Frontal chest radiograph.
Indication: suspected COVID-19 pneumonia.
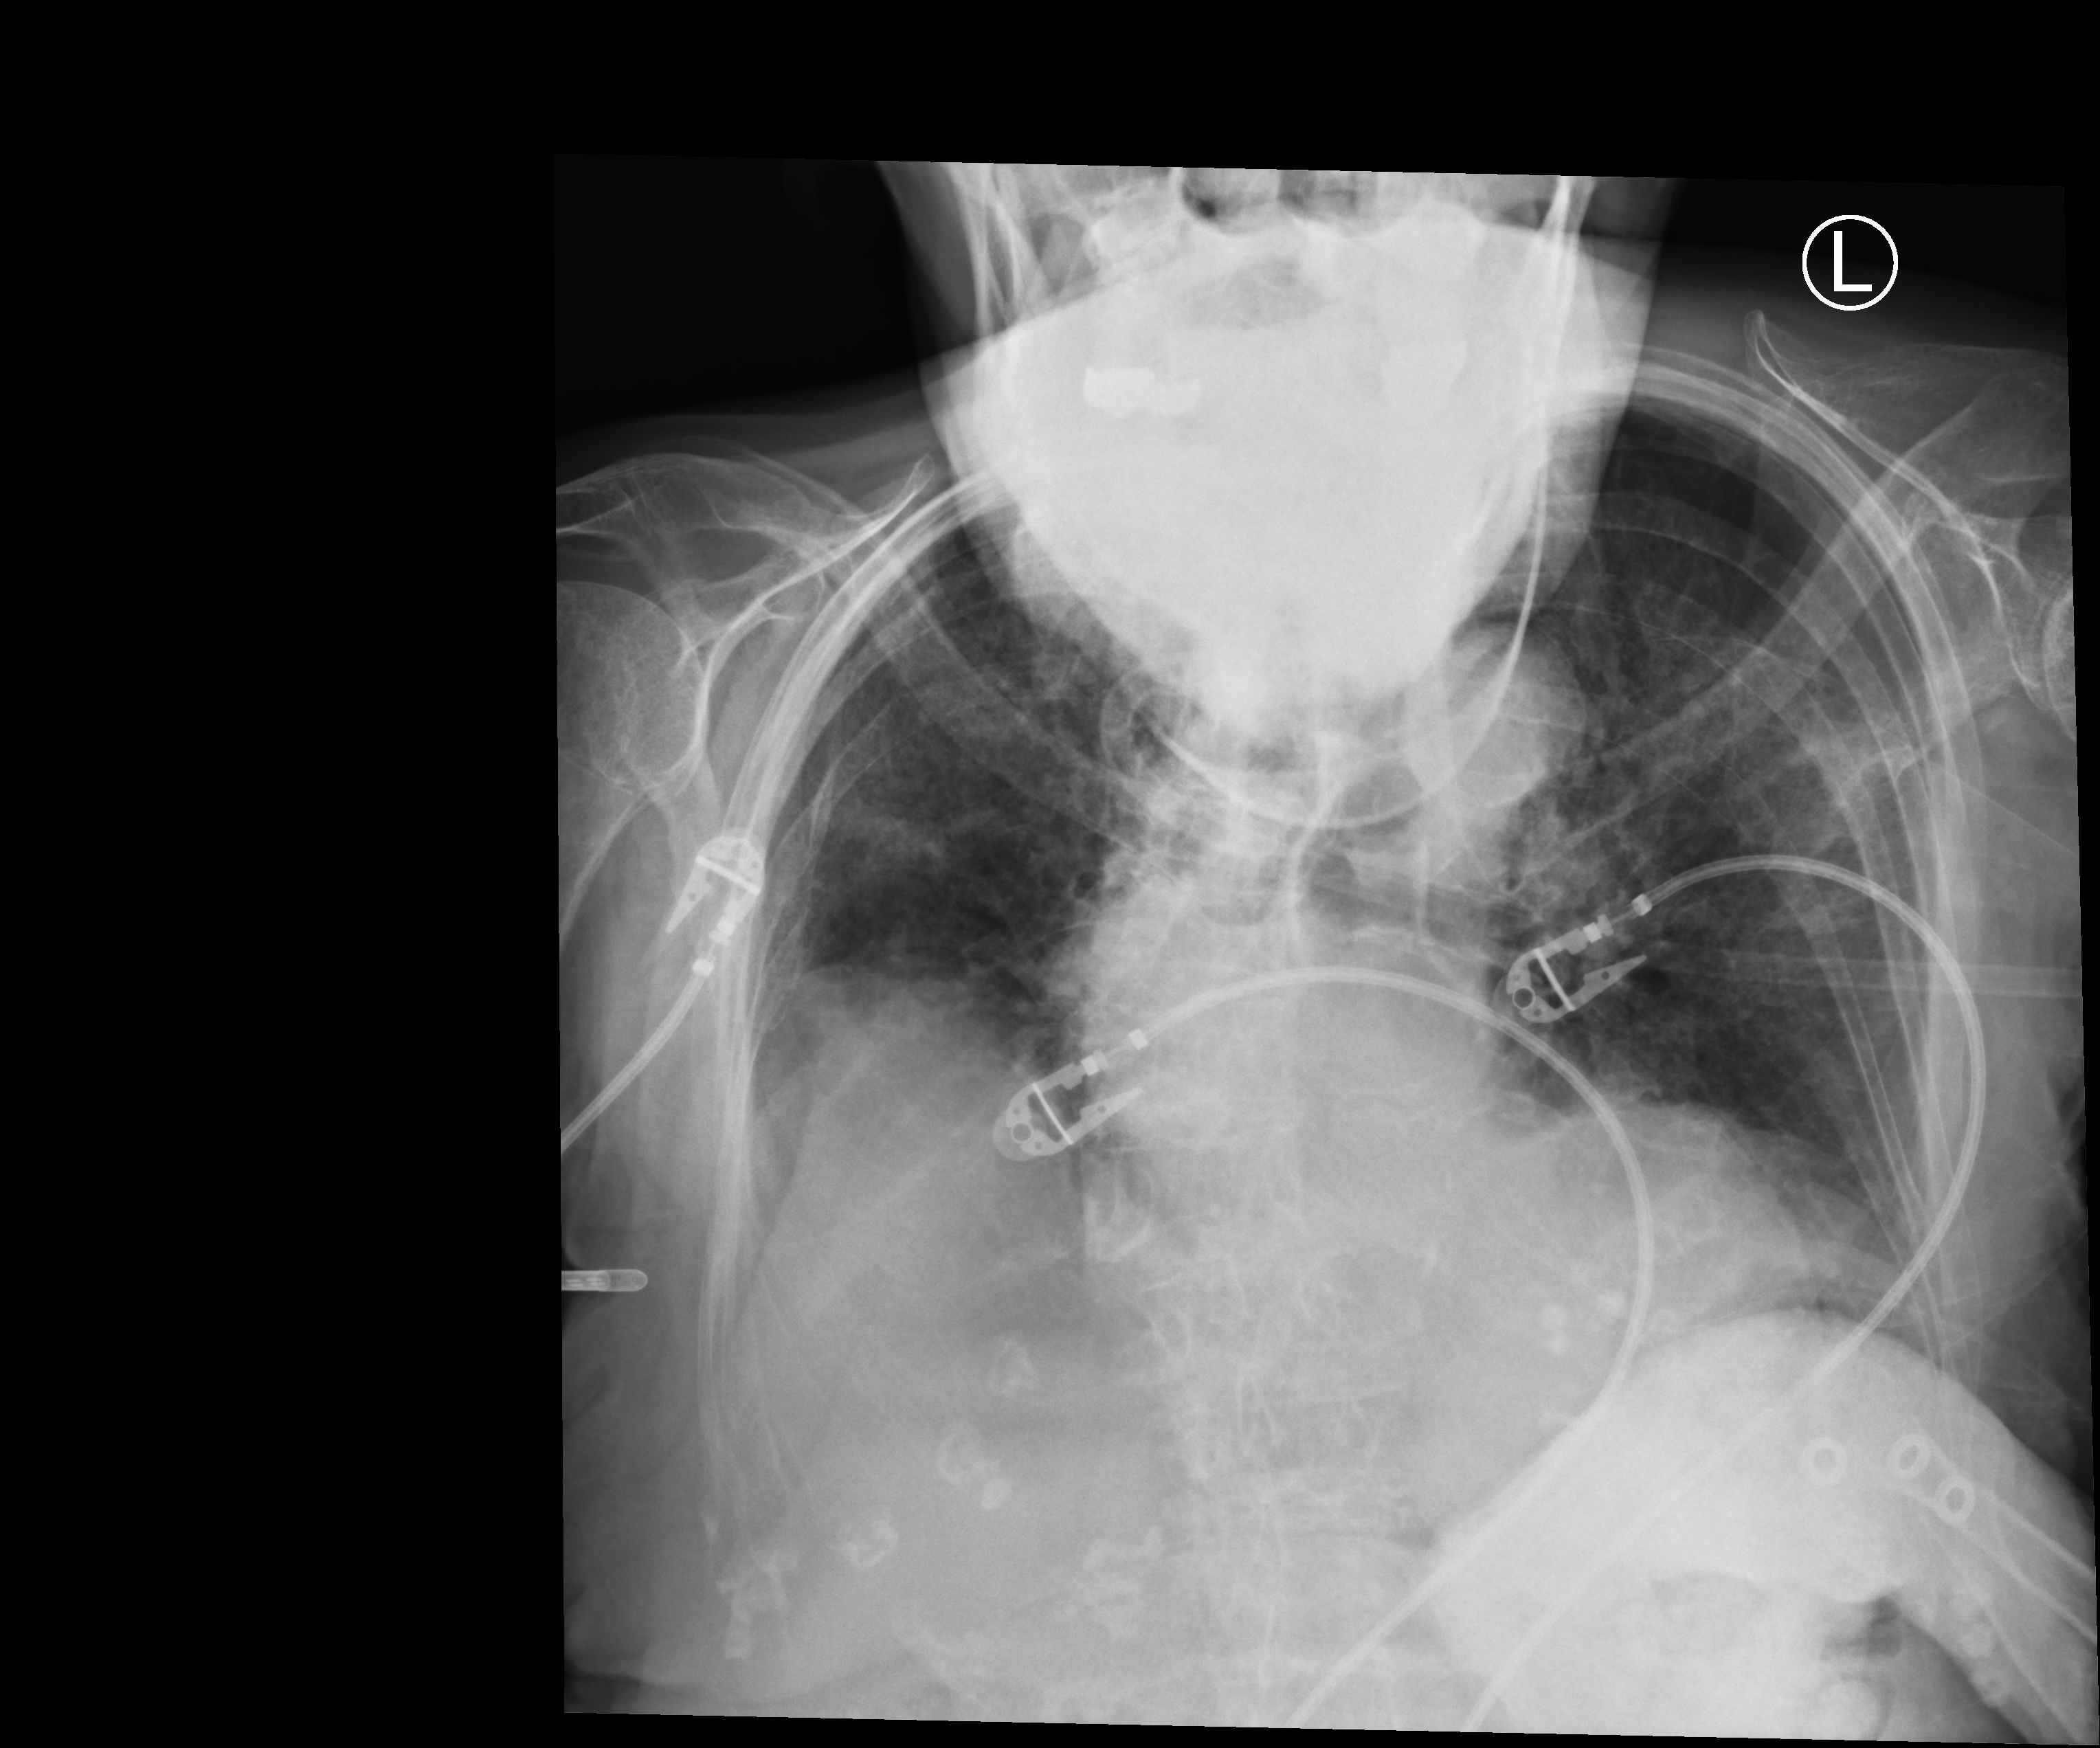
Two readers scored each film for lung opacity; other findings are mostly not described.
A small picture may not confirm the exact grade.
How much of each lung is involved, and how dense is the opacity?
Right lung: clear to one reader; ground-glass opacity involving under 25% to the other. Left lung: one reader saw mixed opacity, mostly ground-glass, involving under 25%; the other saw ground-glass opacity, involving 25–50%.